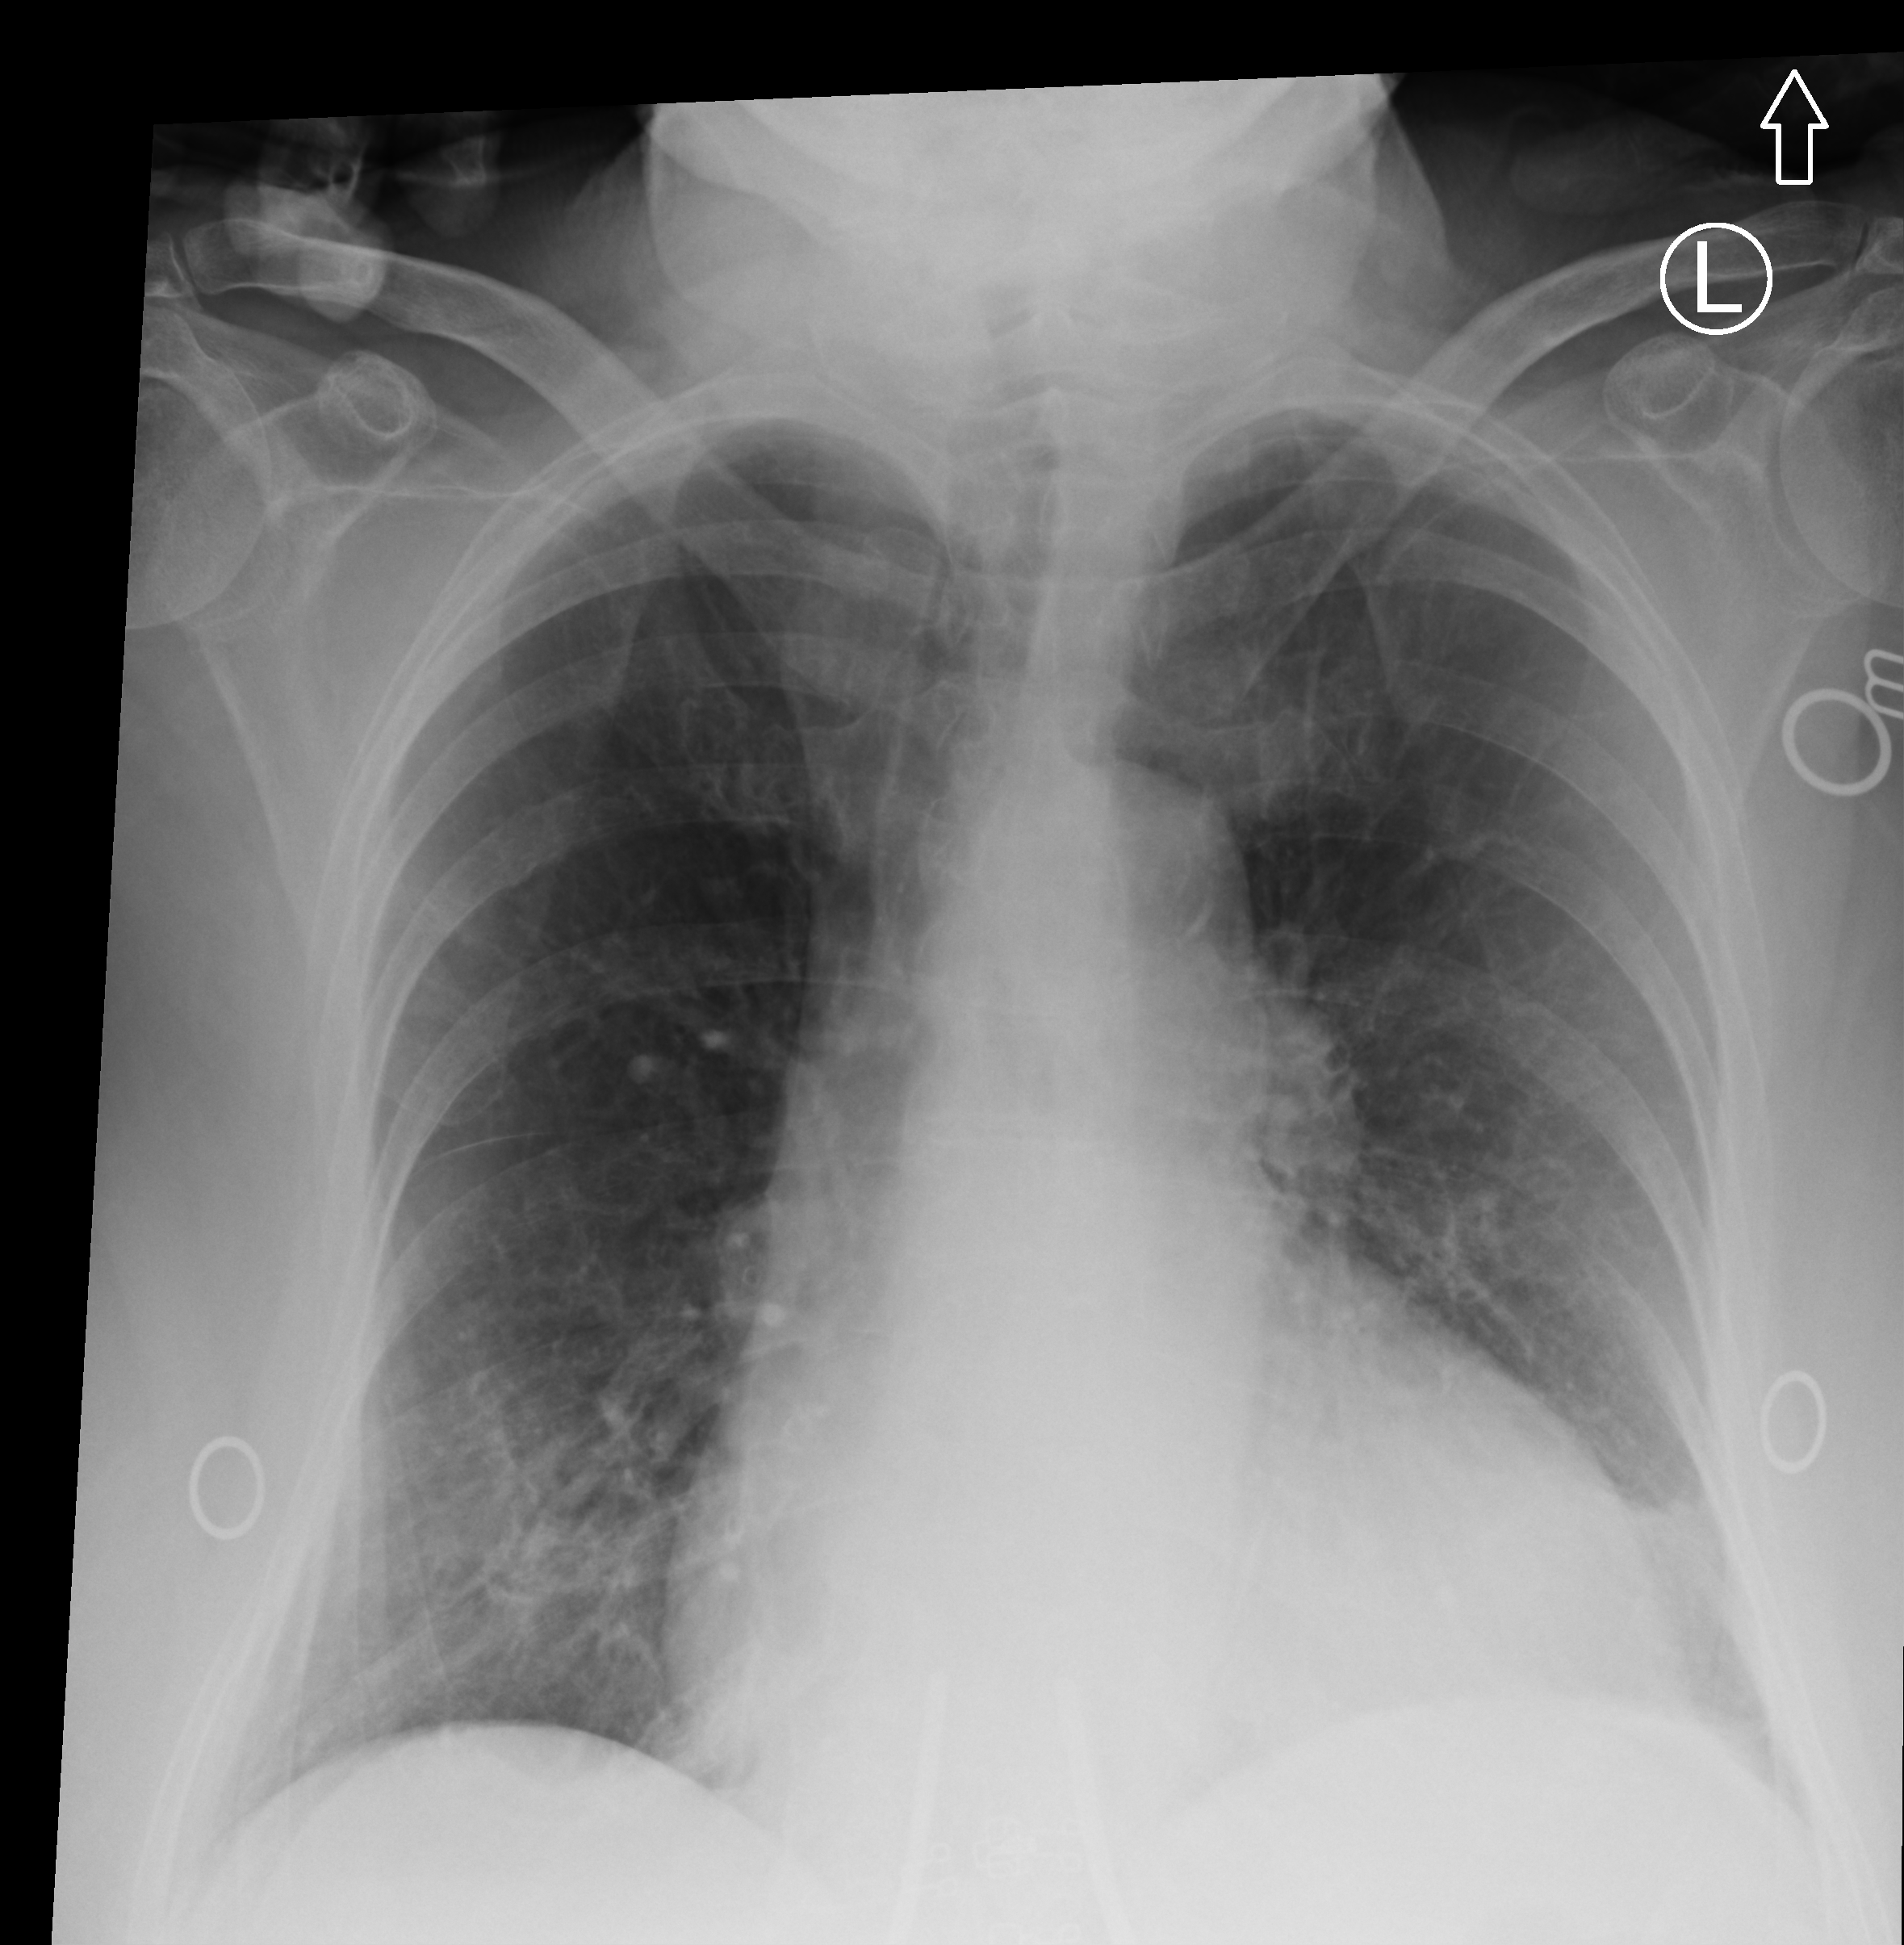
Frontal chest radiograph.
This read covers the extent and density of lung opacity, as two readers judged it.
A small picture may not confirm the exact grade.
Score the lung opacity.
Right lung: one reader saw mixed opacity, mostly ground-glass, involving under 25%; the other saw ground-glass opacity, involving under 25%. Left lung: one reader saw mixed opacity, mostly ground-glass, involving 25–50%; the other saw ground-glass opacity, involving under 25%.